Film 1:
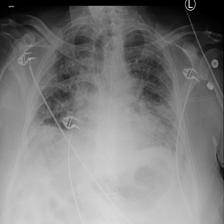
Frontal chest radiograph.
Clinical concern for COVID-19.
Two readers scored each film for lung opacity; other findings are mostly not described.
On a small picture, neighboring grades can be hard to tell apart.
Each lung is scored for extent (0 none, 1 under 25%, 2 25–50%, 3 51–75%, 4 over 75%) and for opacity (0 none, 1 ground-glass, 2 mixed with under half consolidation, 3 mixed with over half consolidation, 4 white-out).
Reader 1: extent right 4, left 4 (total 8); opacity right 1, left 2 (total 3).
Reader 2: extent right 4, left 4 (total 8); opacity right 1, left 2 (total 3).
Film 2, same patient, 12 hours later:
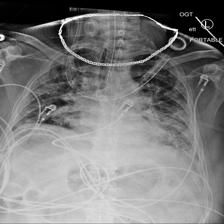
Reader 1: extent right 4, left 4 (total 8); opacity right 1, left 2 (total 3).
Reader 2: extent right 3, left 3 (total 6); opacity right 2, left 3 (total 5).
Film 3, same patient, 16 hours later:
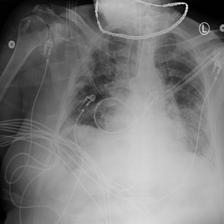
Reader 1: extent right 4, left 3 (total 7); opacity right 1, left 2 (total 3).
Reader 2: extent right 3, left 2 (total 5); opacity right 1, left 2 (total 3).
From the first film to the last, mean total extent fell from 8 to 6 of 8.